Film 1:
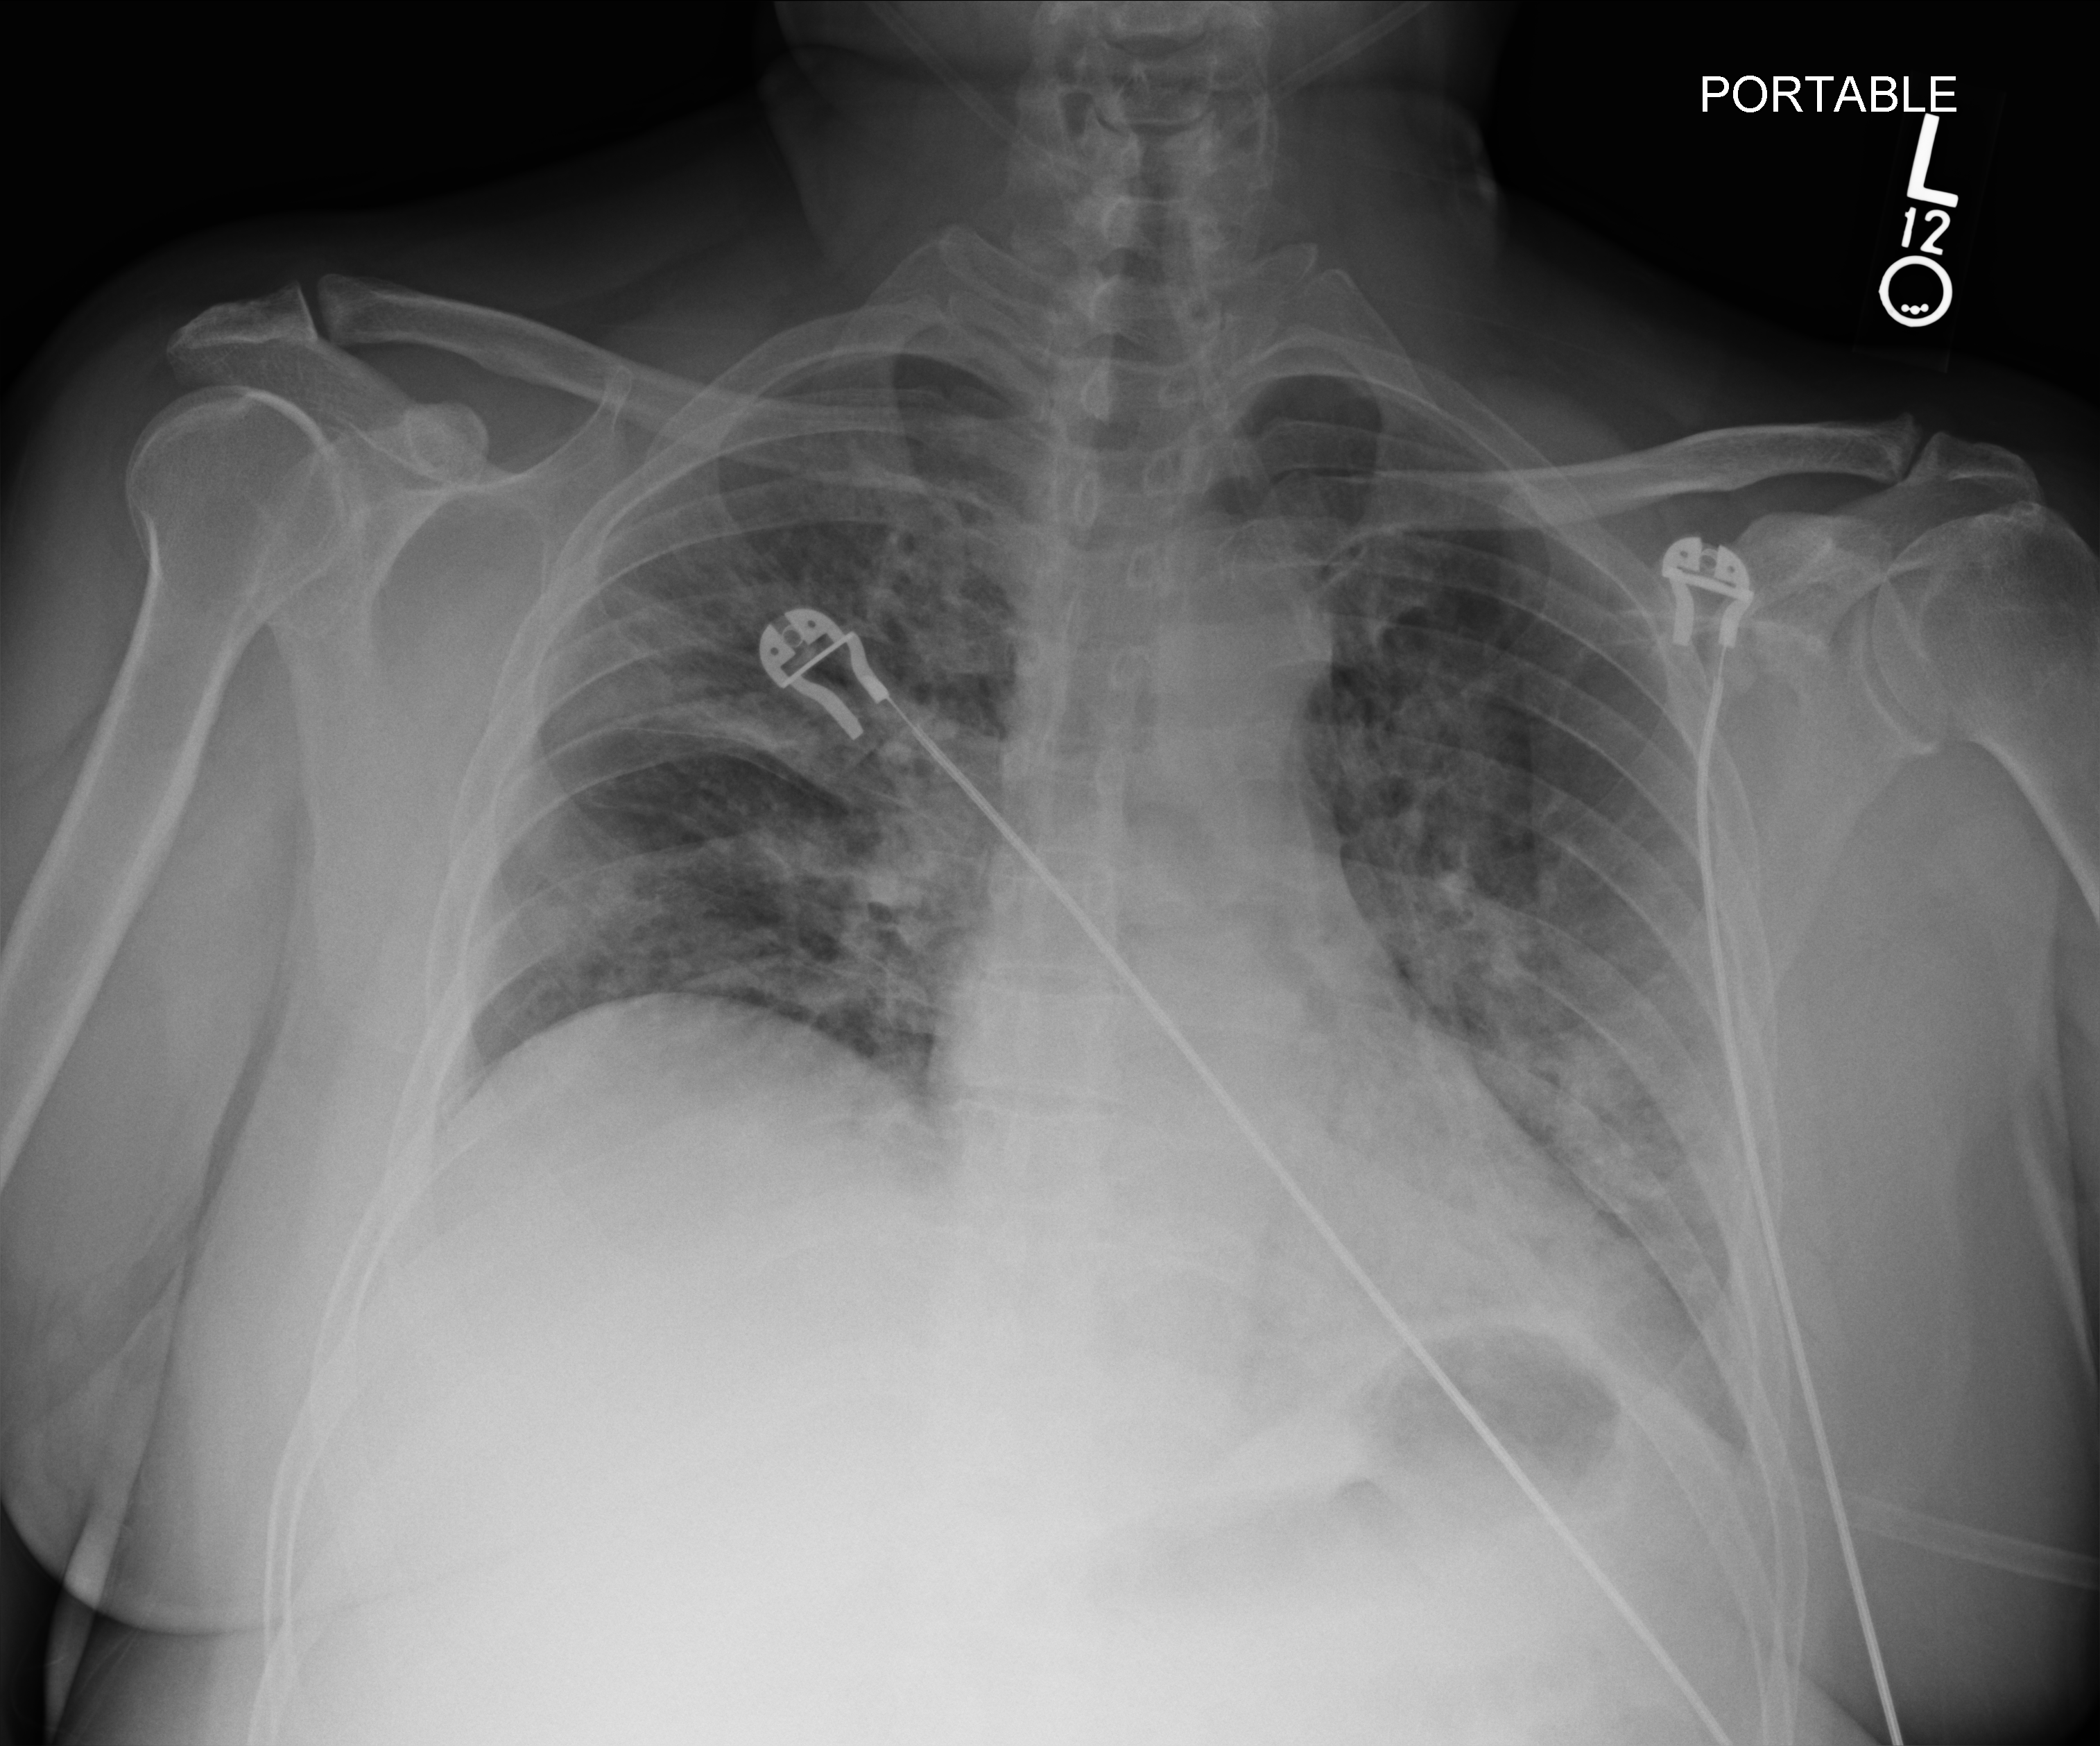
Chest X-ray, frontal view.
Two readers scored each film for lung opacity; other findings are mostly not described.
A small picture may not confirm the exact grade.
Right lung: one reader saw mixed opacity, mostly consolidation, involving 51–75%; the other saw mixed opacity, mostly ground-glass, involving 51–75%. Left lung: mixed opacity, mostly consolidation, involving 25–75% (readers differ).
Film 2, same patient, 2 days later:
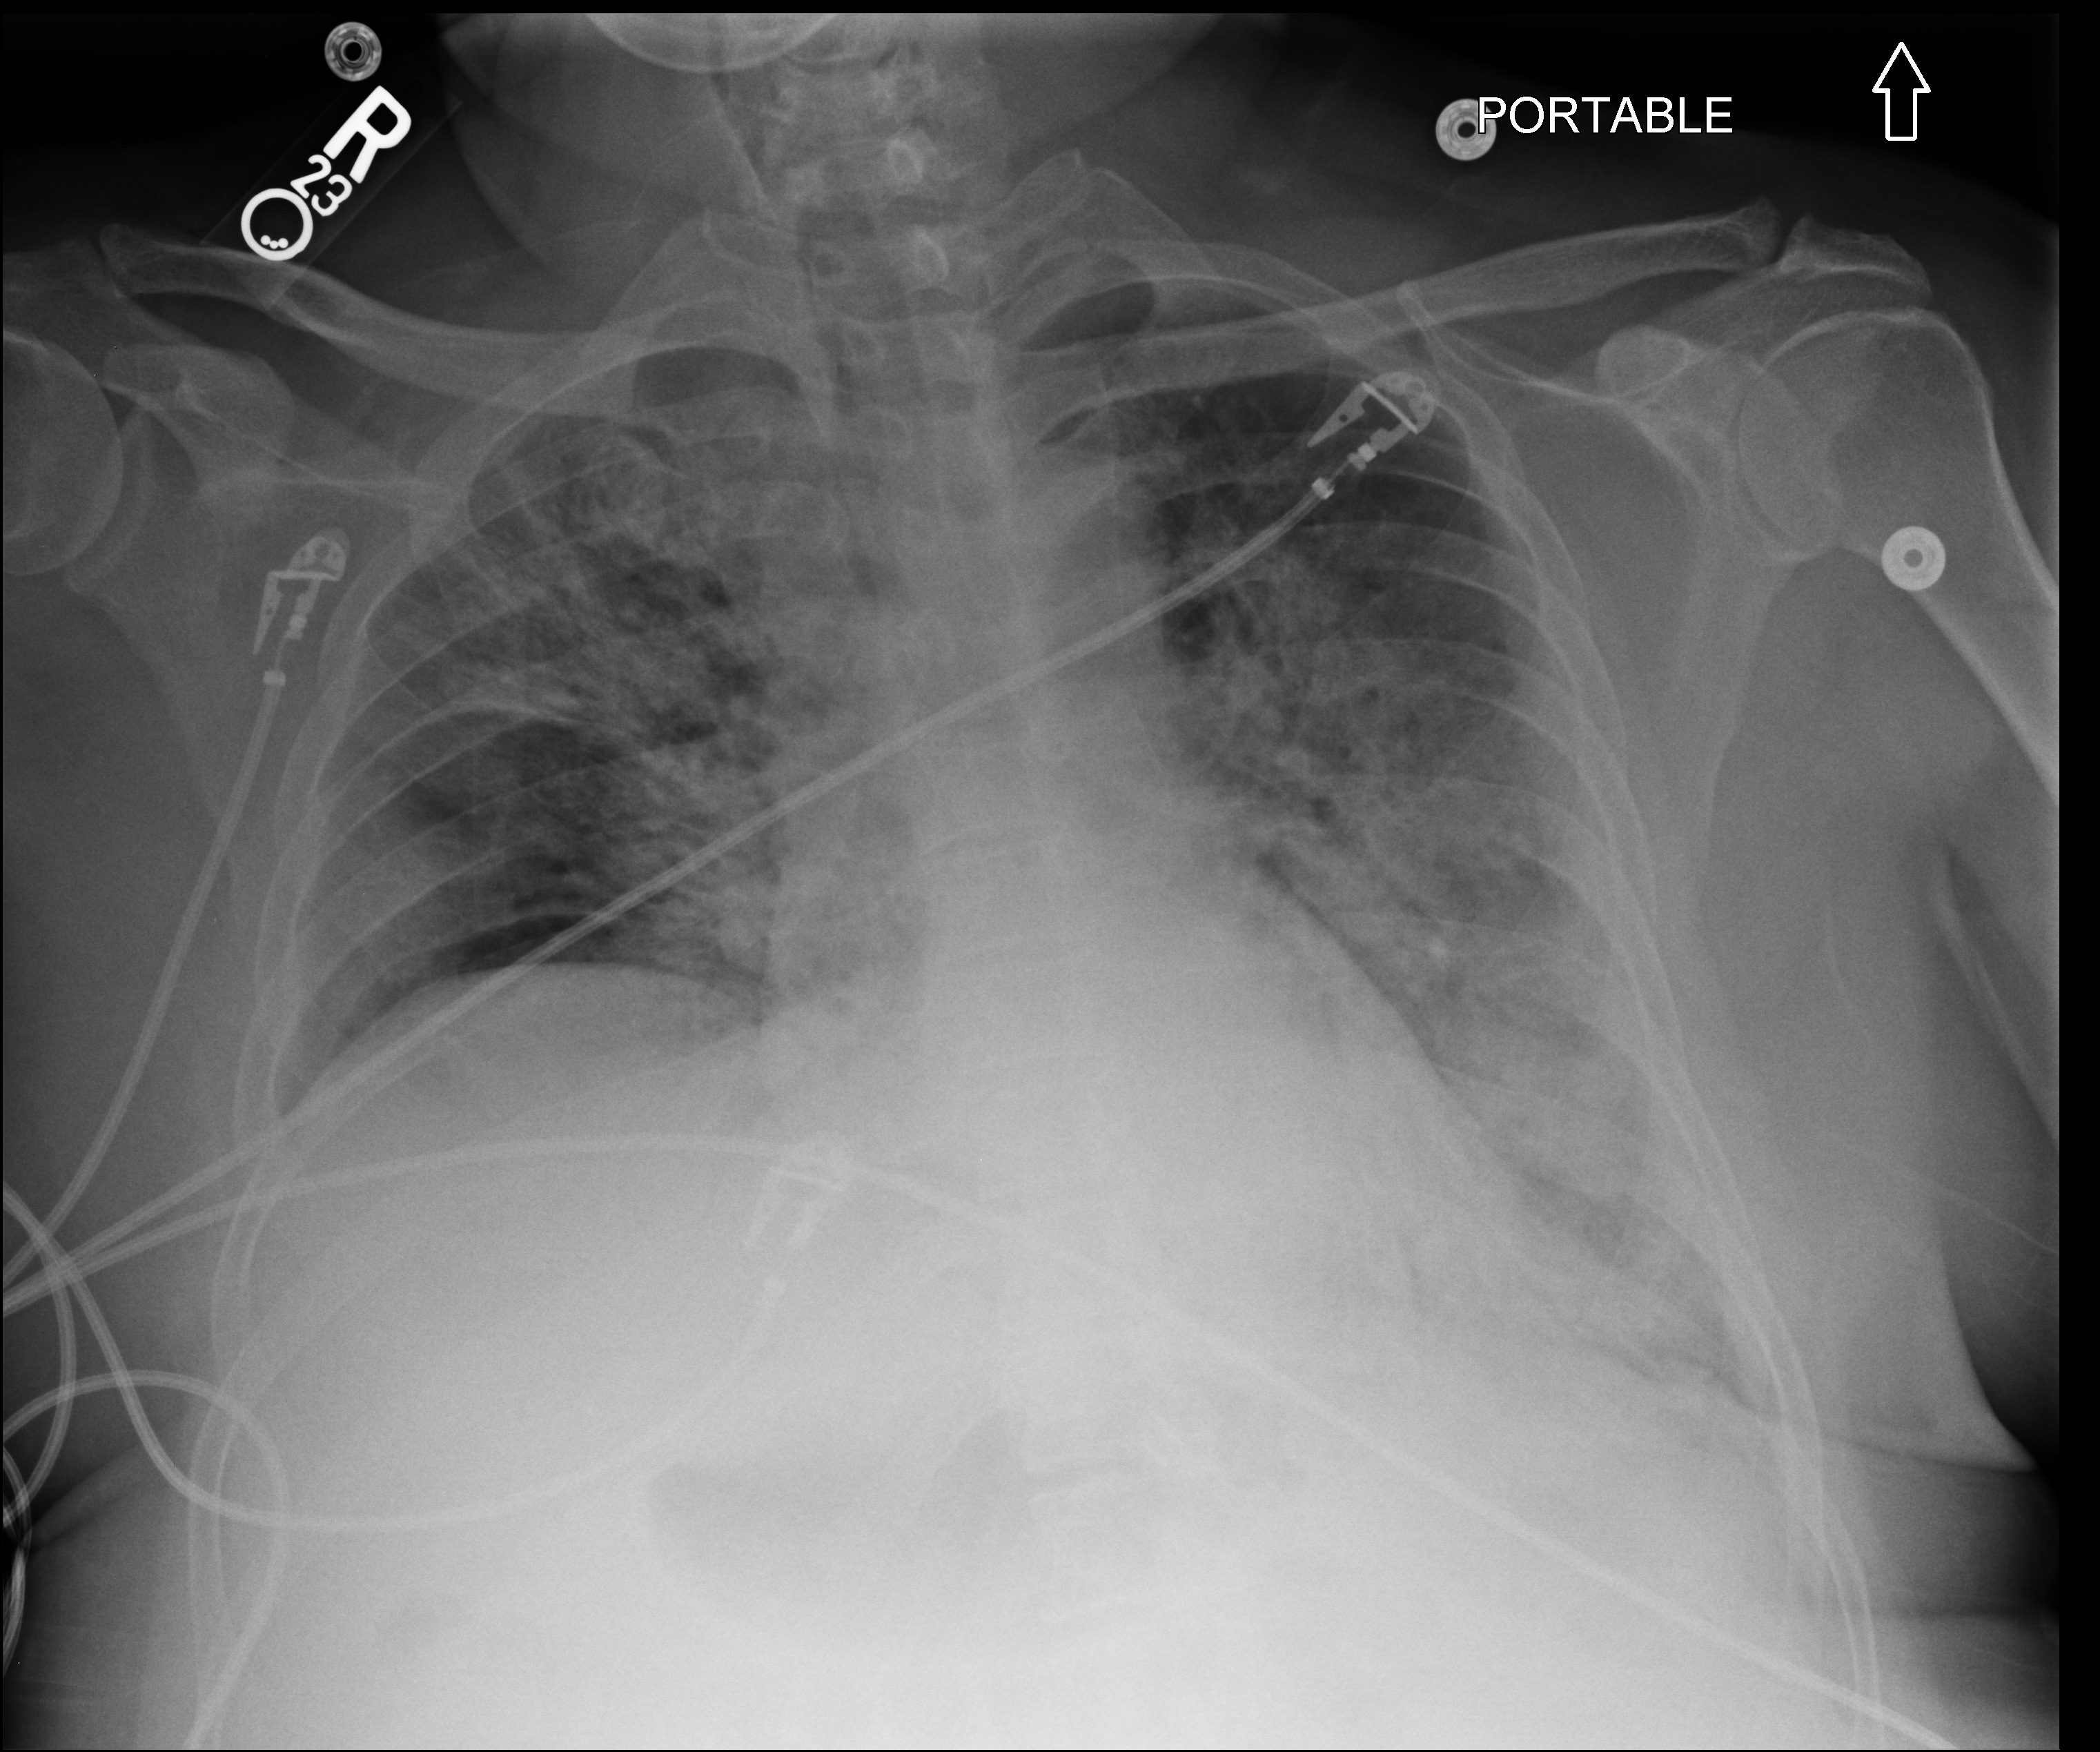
Right lung: mixed opacity, mostly consolidation, involving 51–100% (readers differ). Left lung: mixed opacity, mostly consolidation, involving 51–100% (readers differ).
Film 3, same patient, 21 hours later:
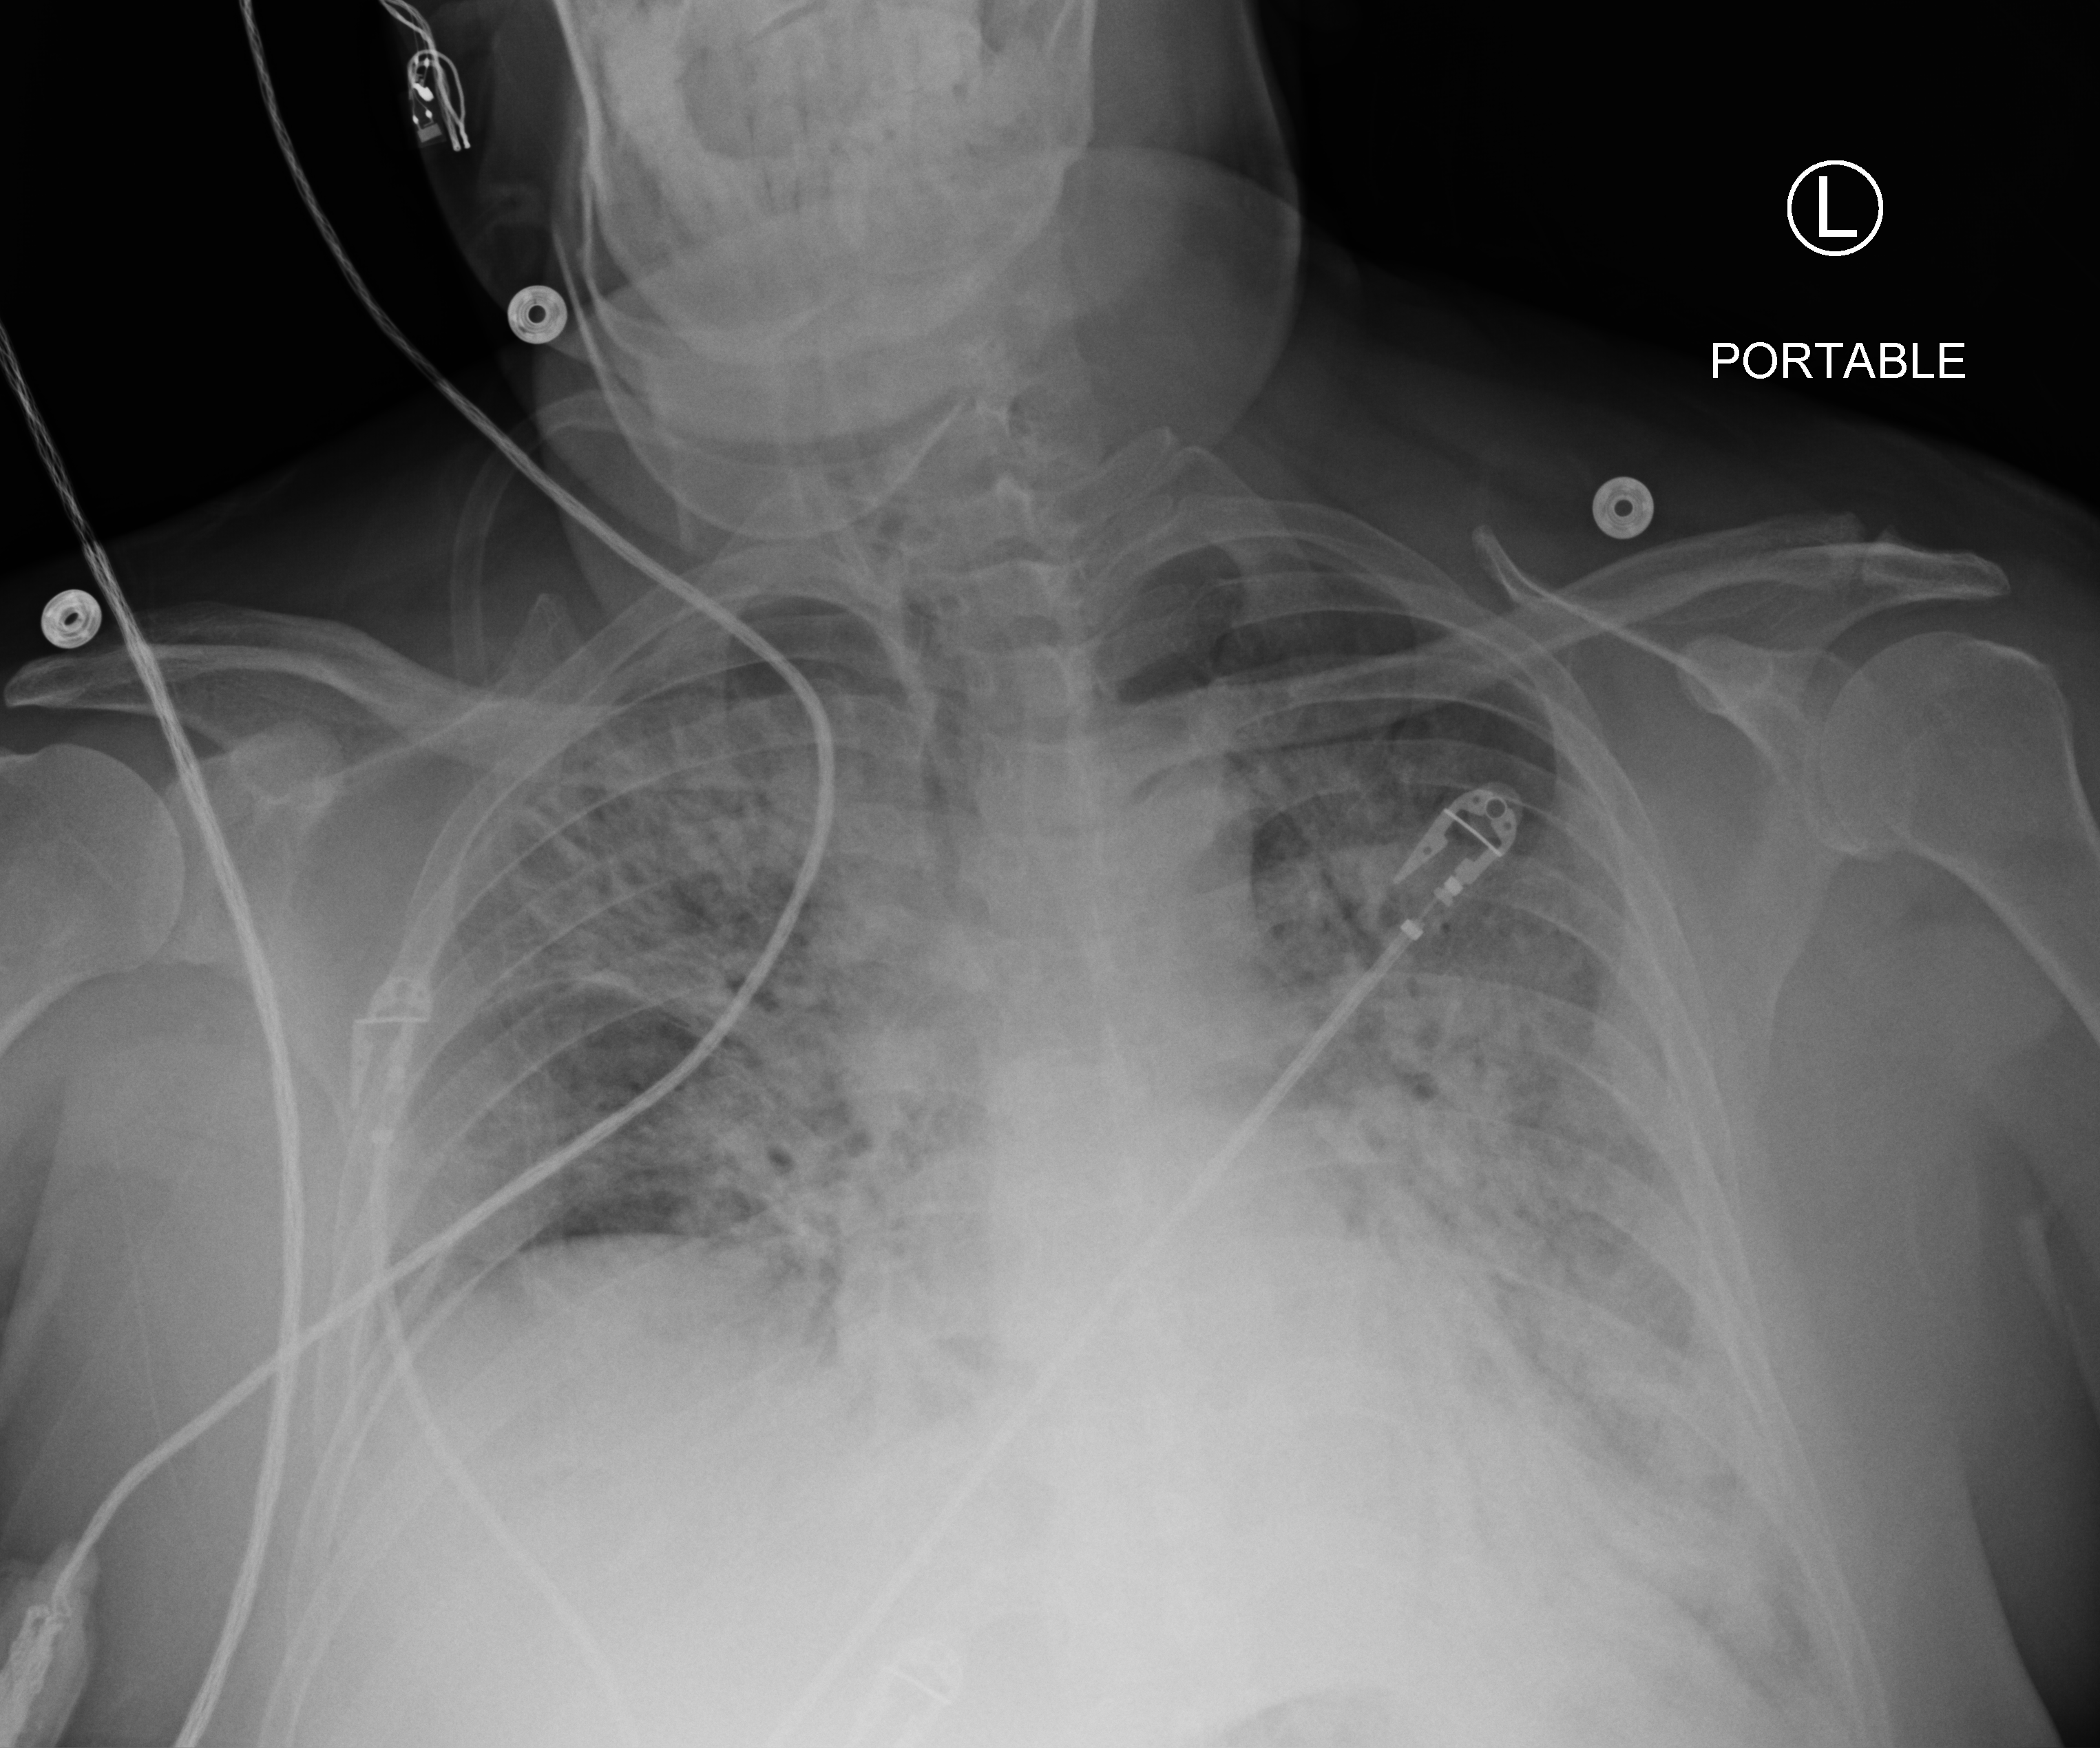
Right lung: mixed opacity, mostly consolidation, involving over 75%. Left lung: mixed opacity, mostly consolidation, involving over 75%.
Mean total extent rose from 5.5 of 8 on the first film to 8 on the last.